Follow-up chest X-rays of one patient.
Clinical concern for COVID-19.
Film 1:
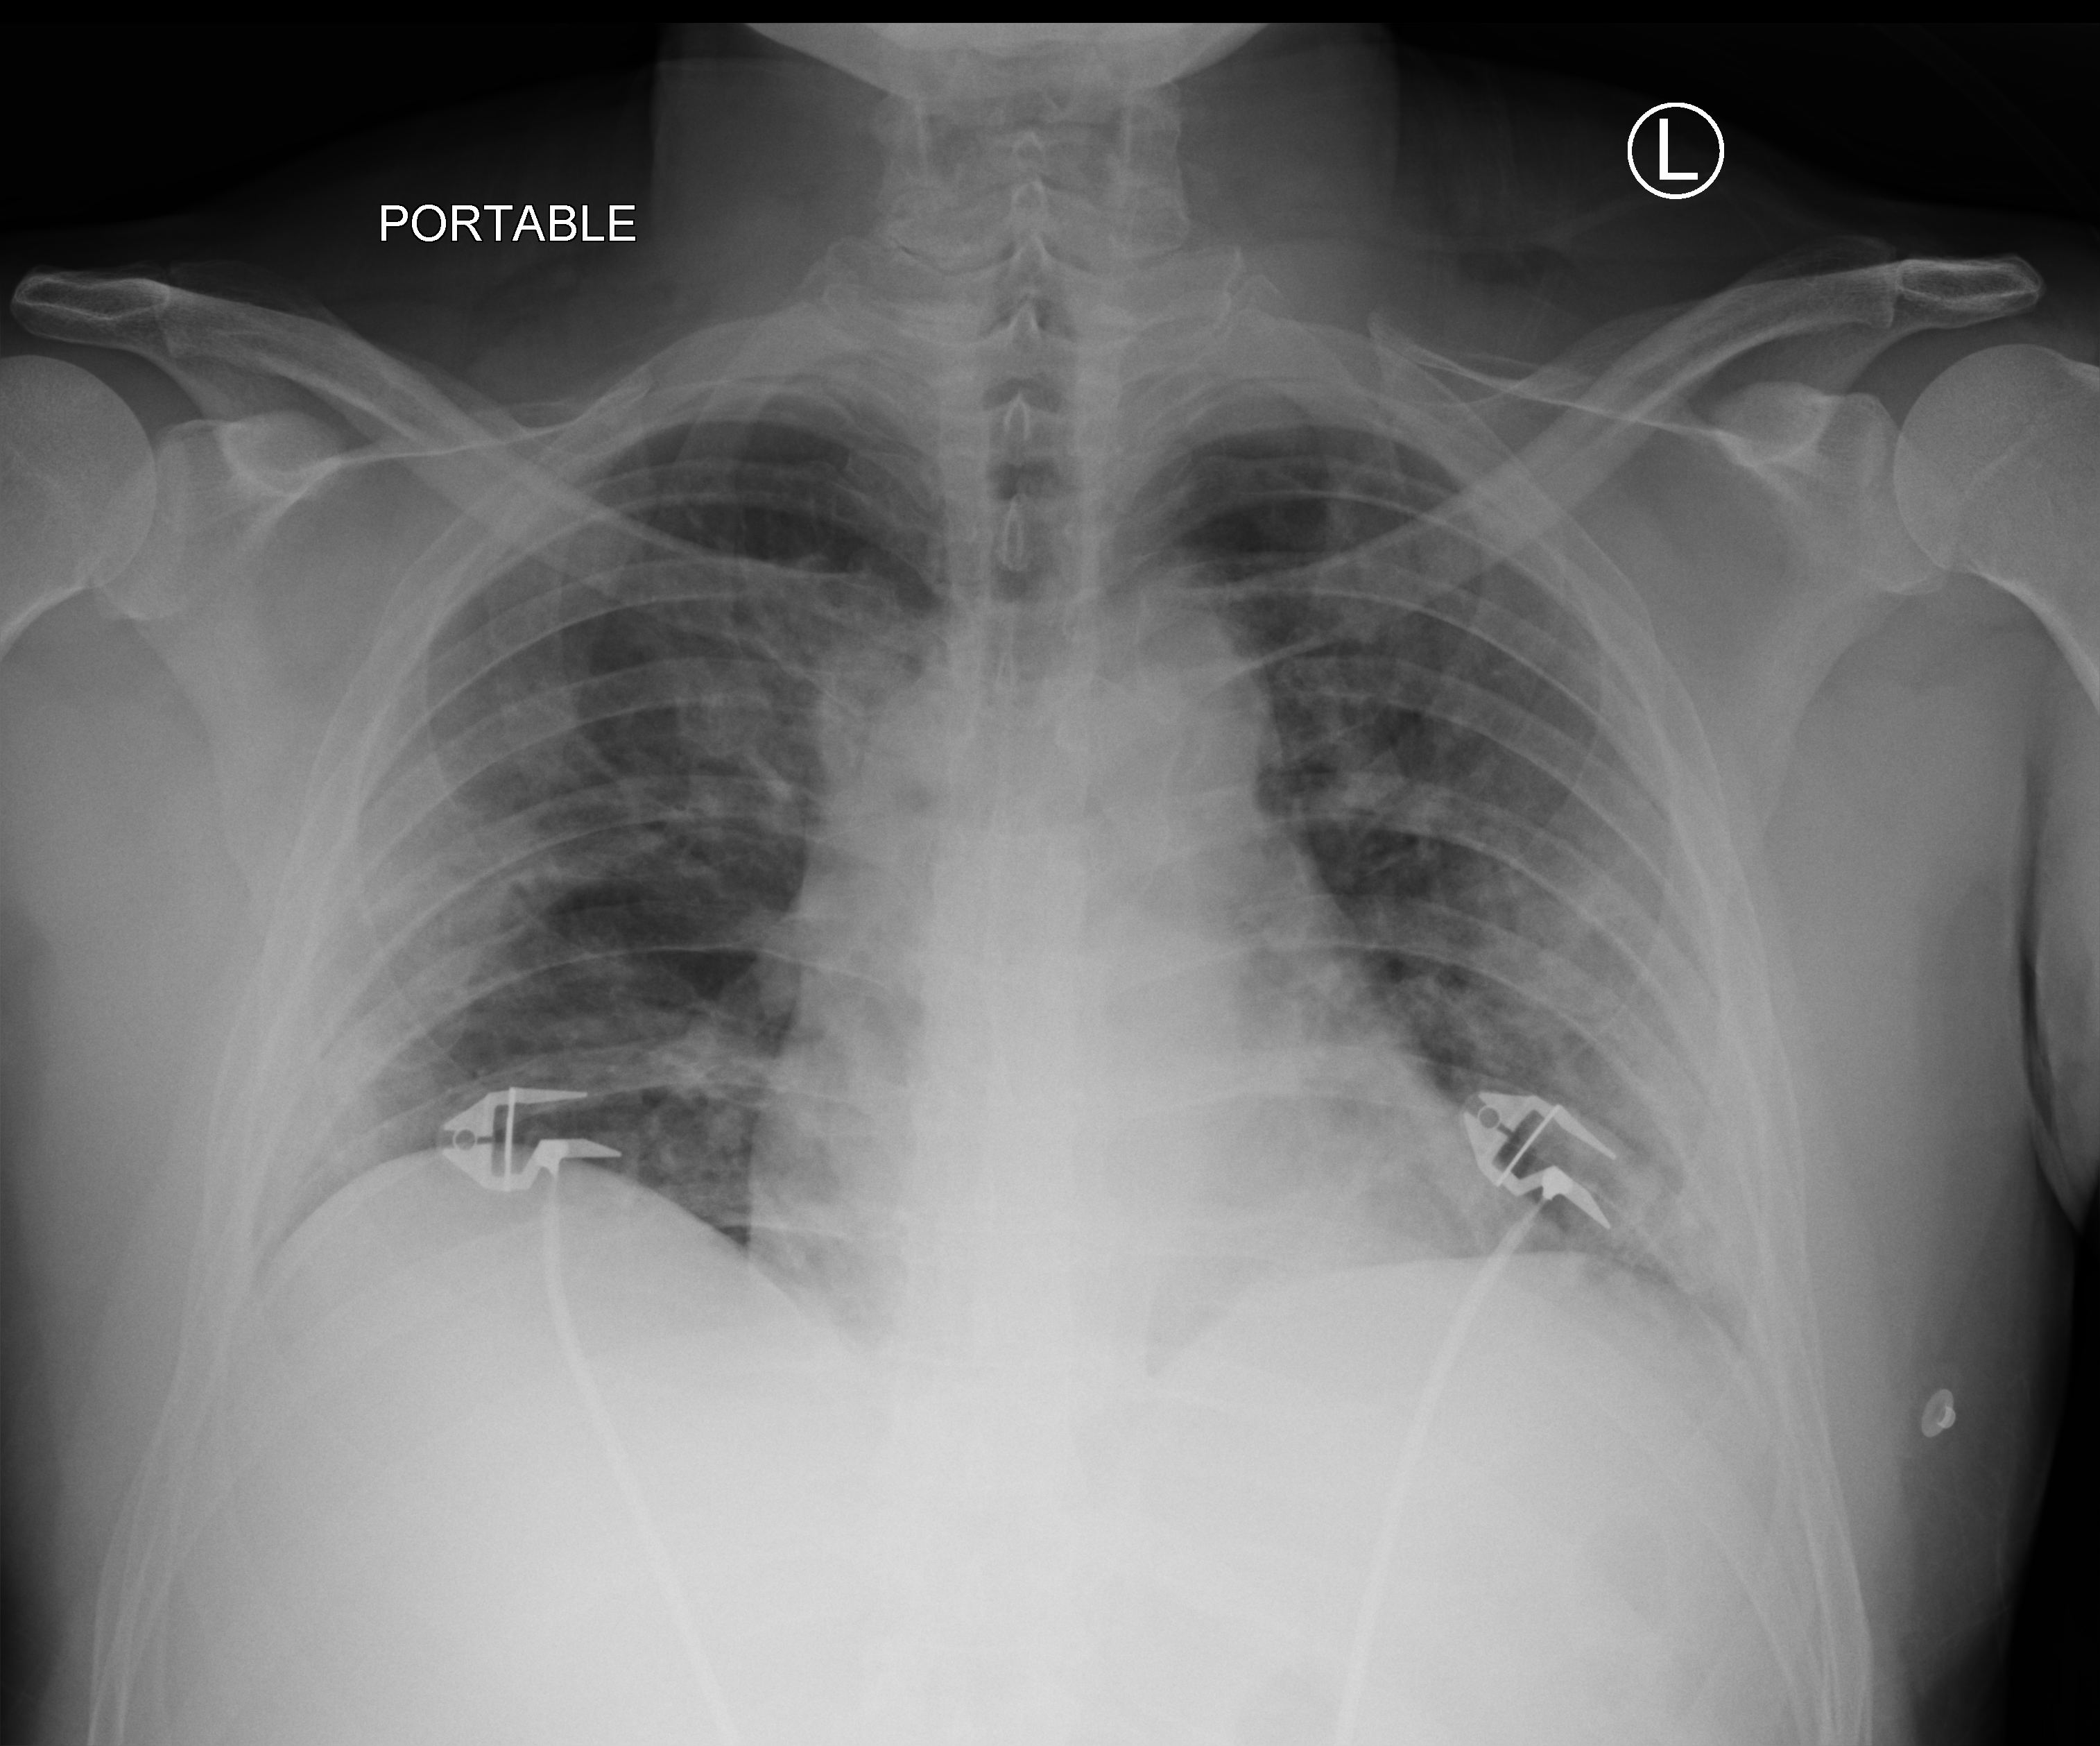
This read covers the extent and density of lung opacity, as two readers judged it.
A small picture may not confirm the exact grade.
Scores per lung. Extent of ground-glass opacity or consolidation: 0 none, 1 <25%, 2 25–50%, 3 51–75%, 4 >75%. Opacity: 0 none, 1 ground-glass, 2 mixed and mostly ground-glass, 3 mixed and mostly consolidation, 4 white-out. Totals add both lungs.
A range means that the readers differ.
Right lung extent 2, opacity 1; left lung extent 2, opacity 1–2. Mean totals: extent 4 of 8, opacity 2.5 of 8.
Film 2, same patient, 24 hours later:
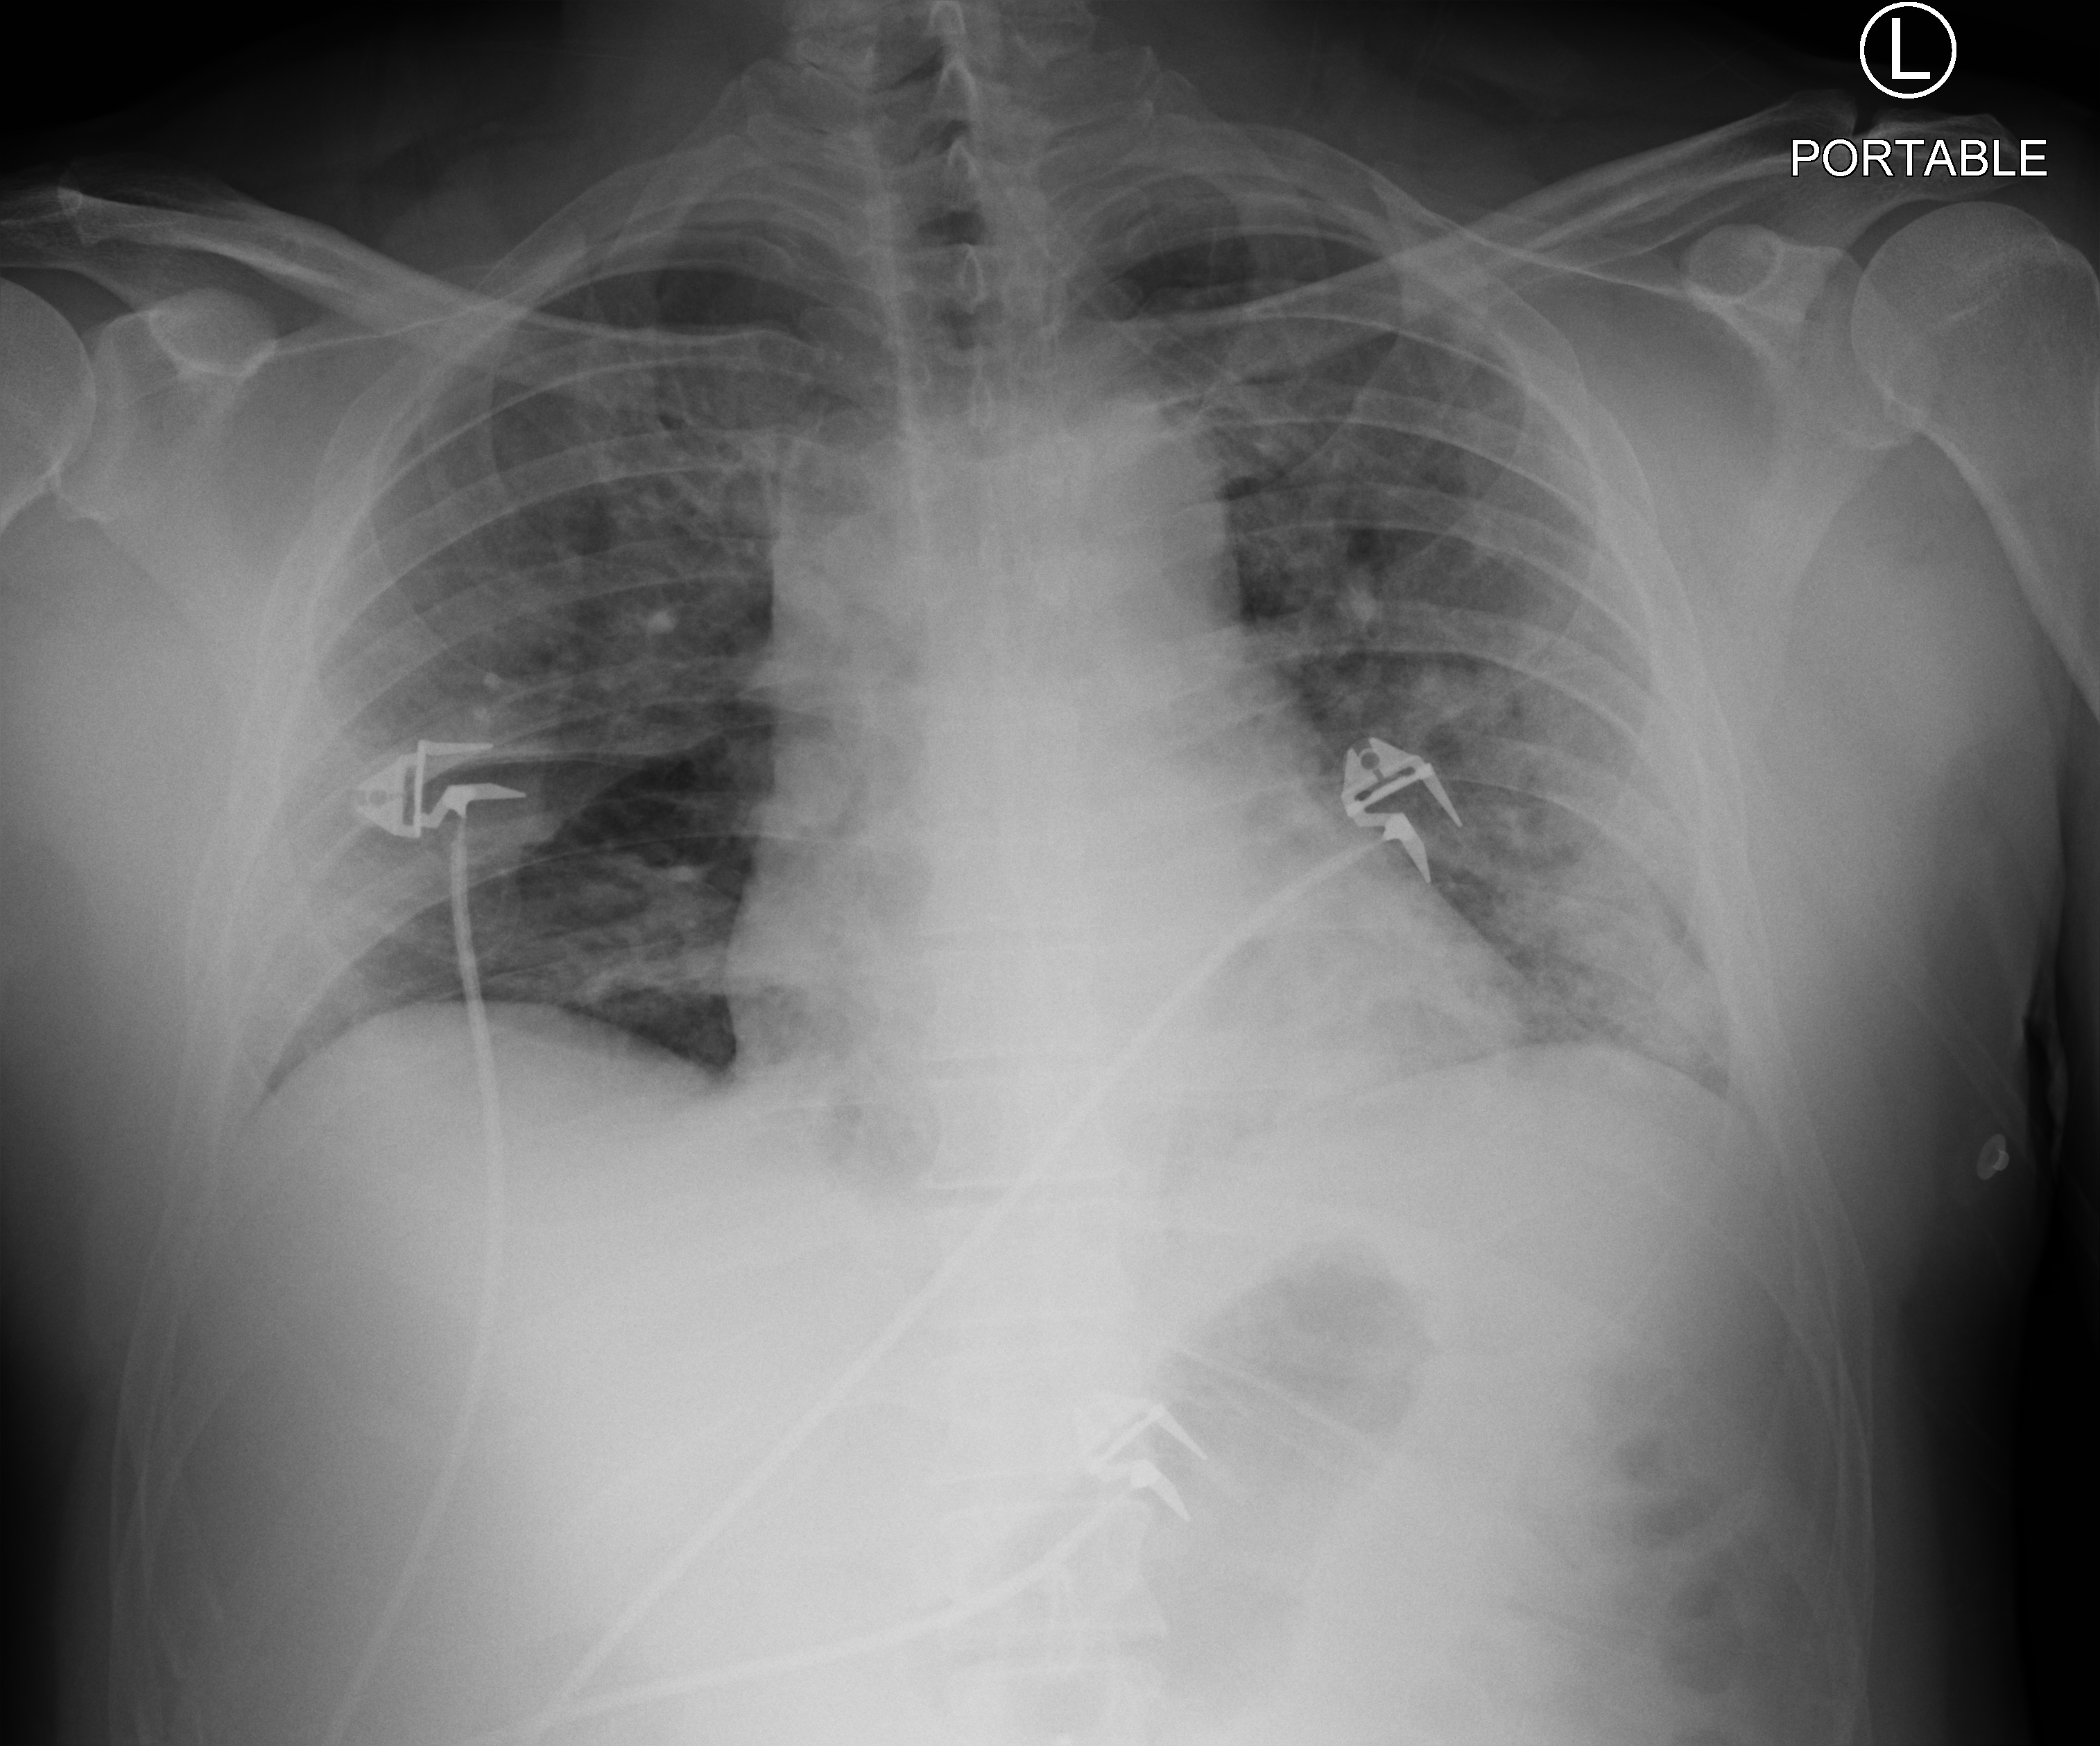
Right lung extent 1, opacity 1; left lung extent 2, opacity 2–3. Mean totals: extent 3 of 8, opacity 3.5 of 8.
From the first film to the last, mean total extent fell from 4 to 3 of 8.